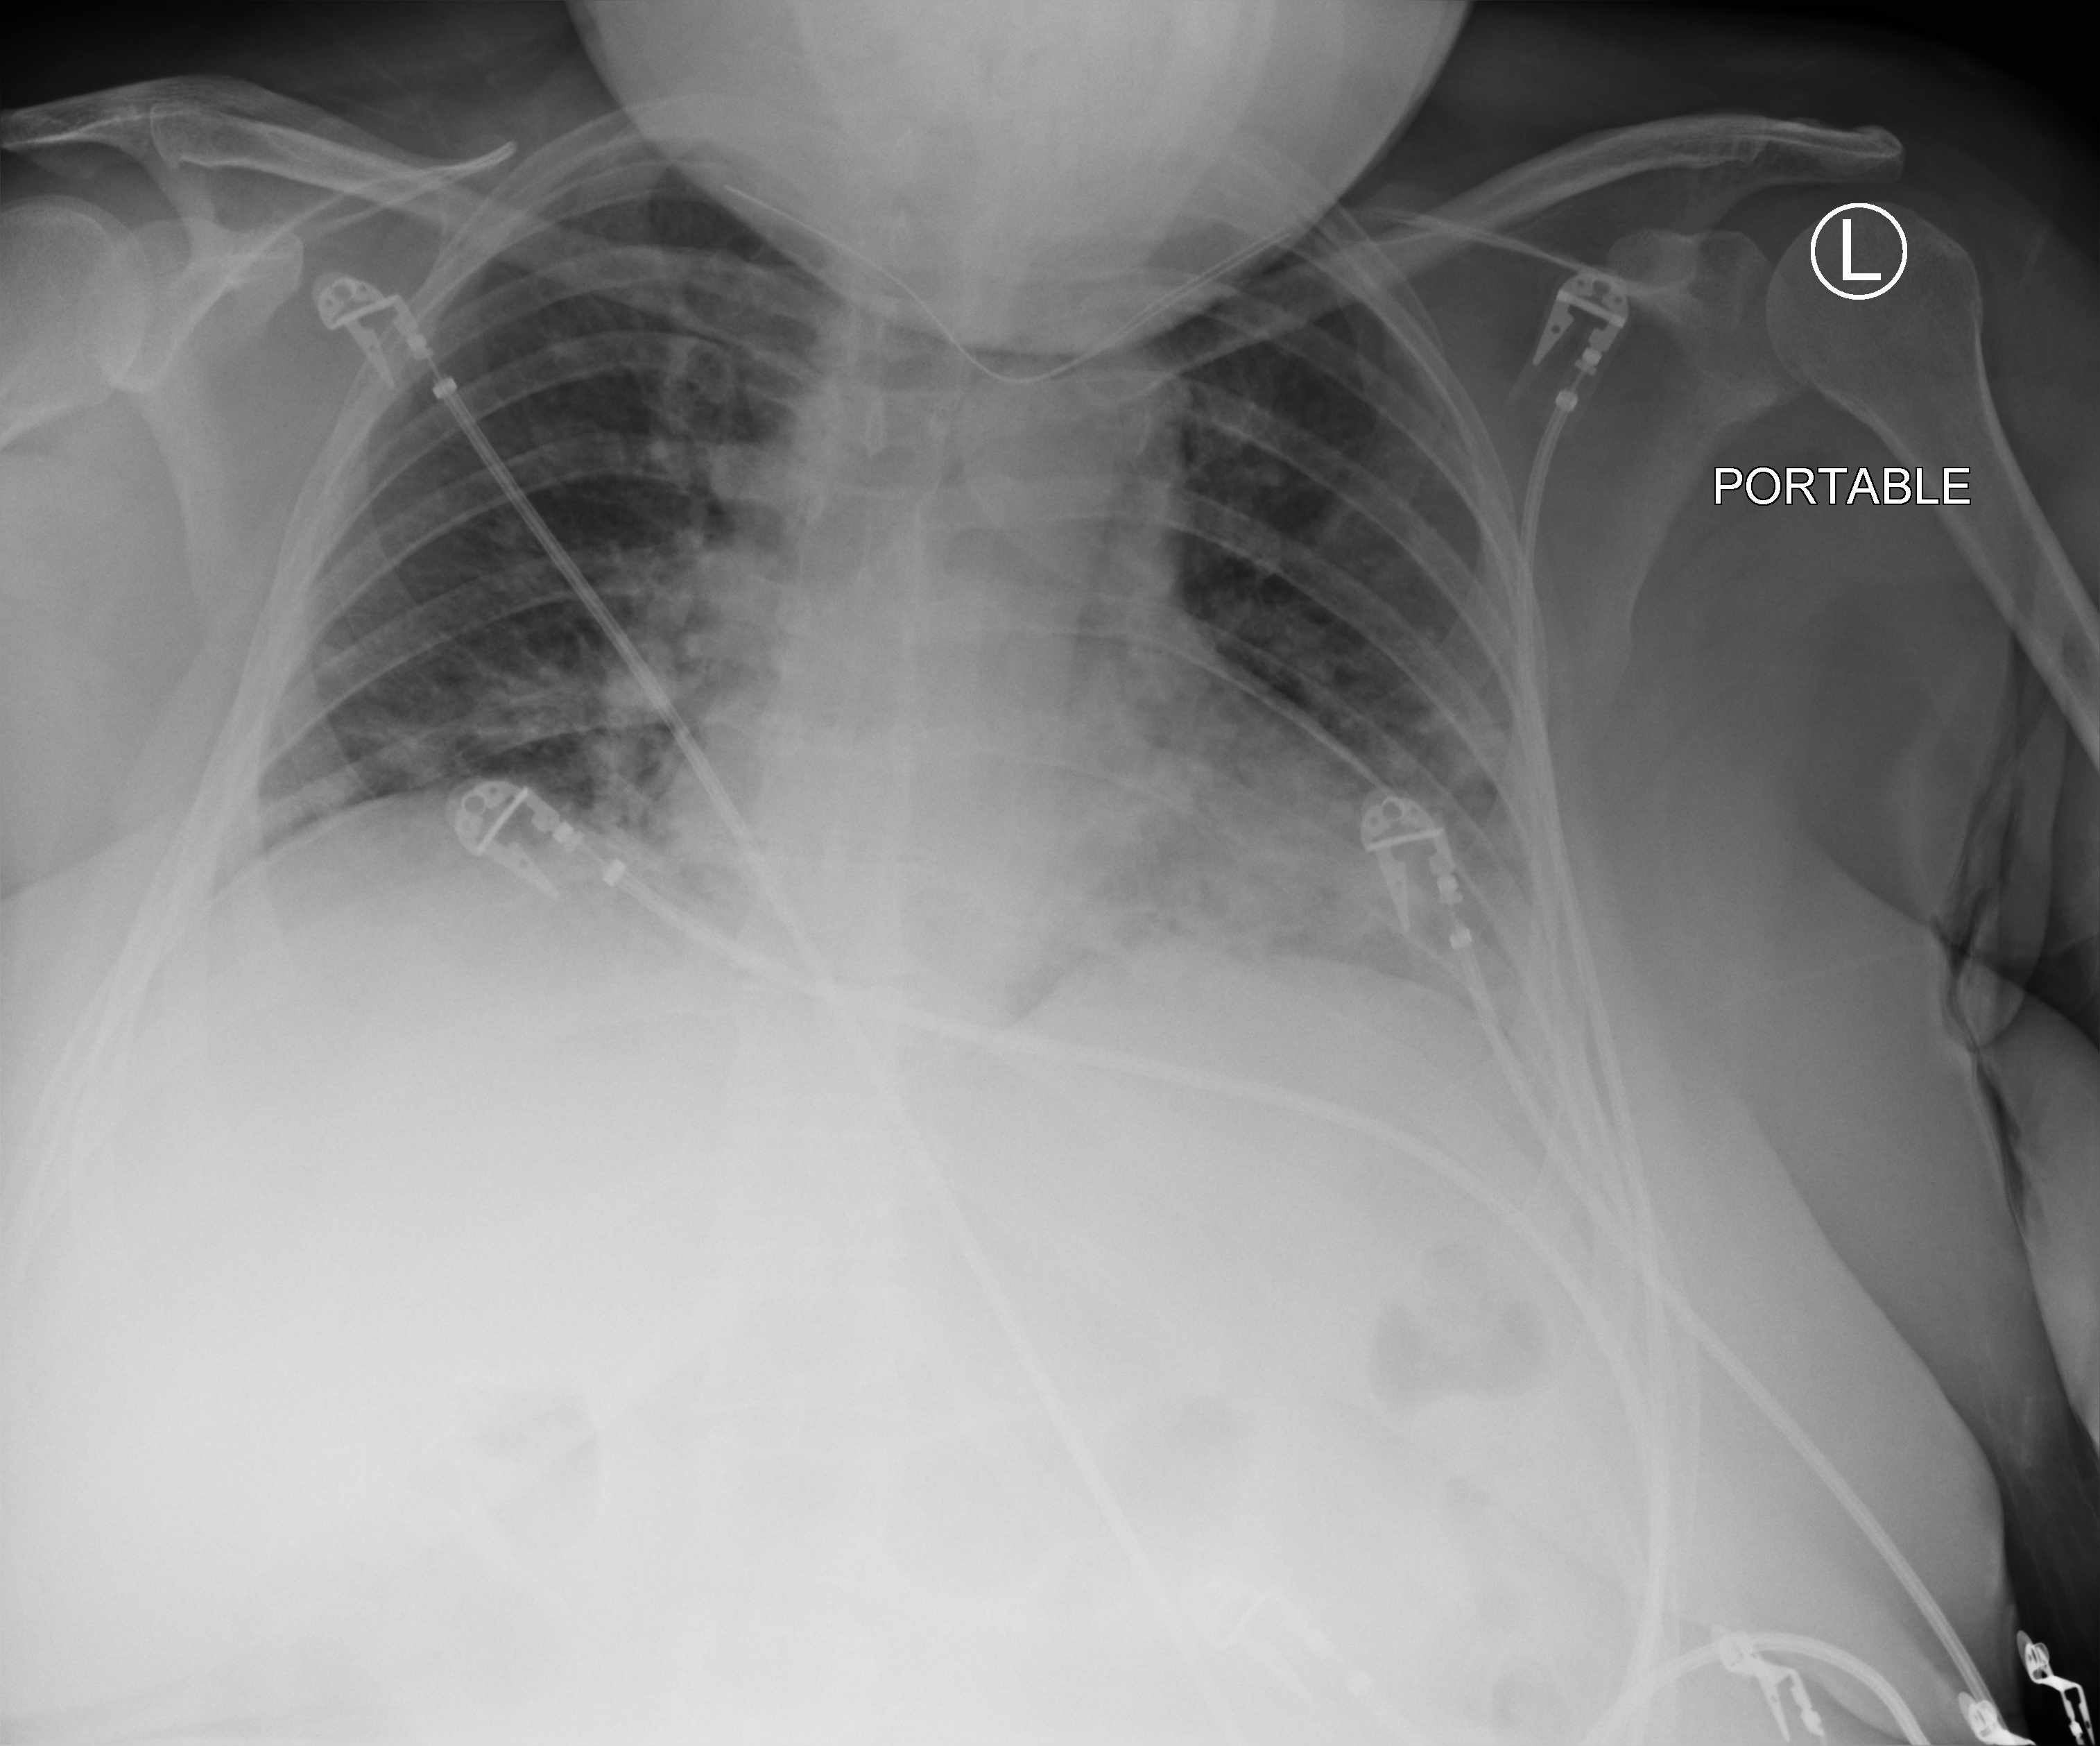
Frontal chest radiograph.
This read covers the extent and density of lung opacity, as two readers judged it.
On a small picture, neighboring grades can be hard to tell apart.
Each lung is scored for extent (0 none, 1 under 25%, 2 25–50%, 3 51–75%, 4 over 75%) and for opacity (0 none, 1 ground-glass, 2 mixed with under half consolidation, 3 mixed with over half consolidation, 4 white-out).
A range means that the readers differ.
Right lung extent 1, opacity 1–2; left lung extent 2, opacity 2. Mean totals: extent 3 of 8, opacity 3.5 of 8.